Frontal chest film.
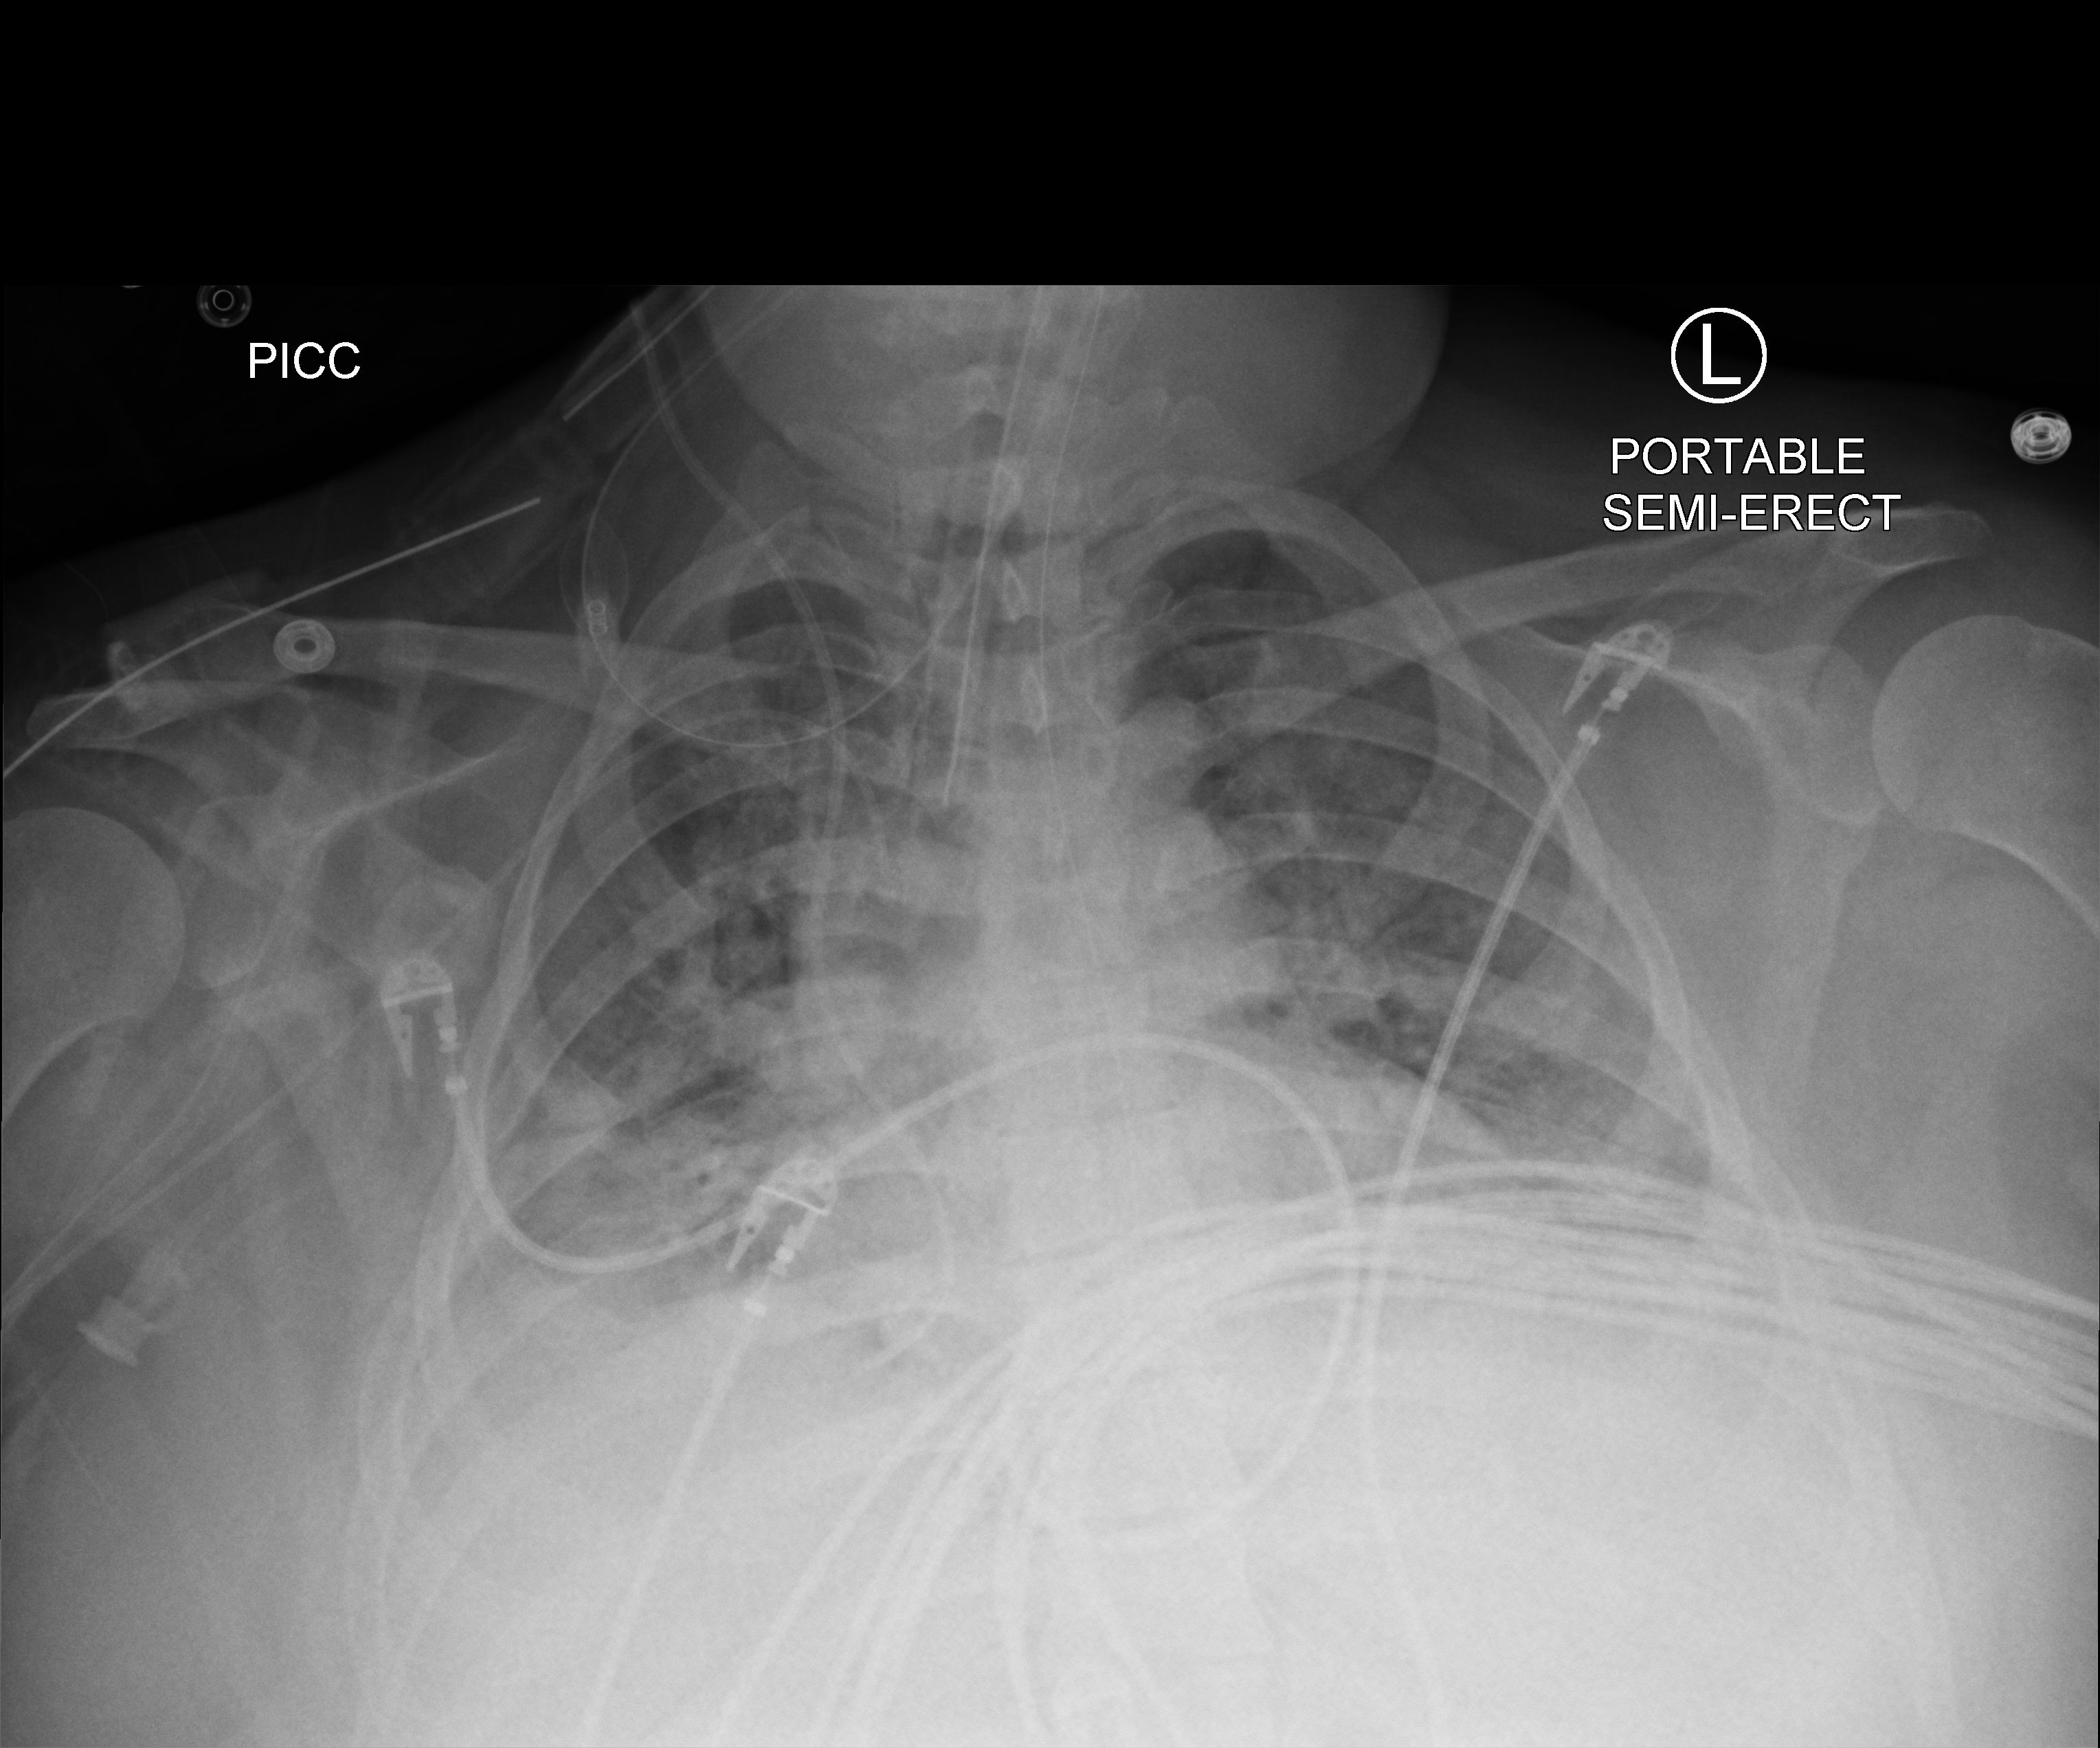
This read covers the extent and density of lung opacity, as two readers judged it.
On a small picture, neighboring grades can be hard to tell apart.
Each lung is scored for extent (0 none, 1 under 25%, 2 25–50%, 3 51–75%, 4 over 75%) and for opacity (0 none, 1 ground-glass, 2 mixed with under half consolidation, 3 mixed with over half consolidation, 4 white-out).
Reader 1: extent right 4, left 4 (total 8); opacity right 2, left 2 (total 4).
Reader 2: extent right 3, left 3 (total 6); opacity right 2, left 2 (total 4).